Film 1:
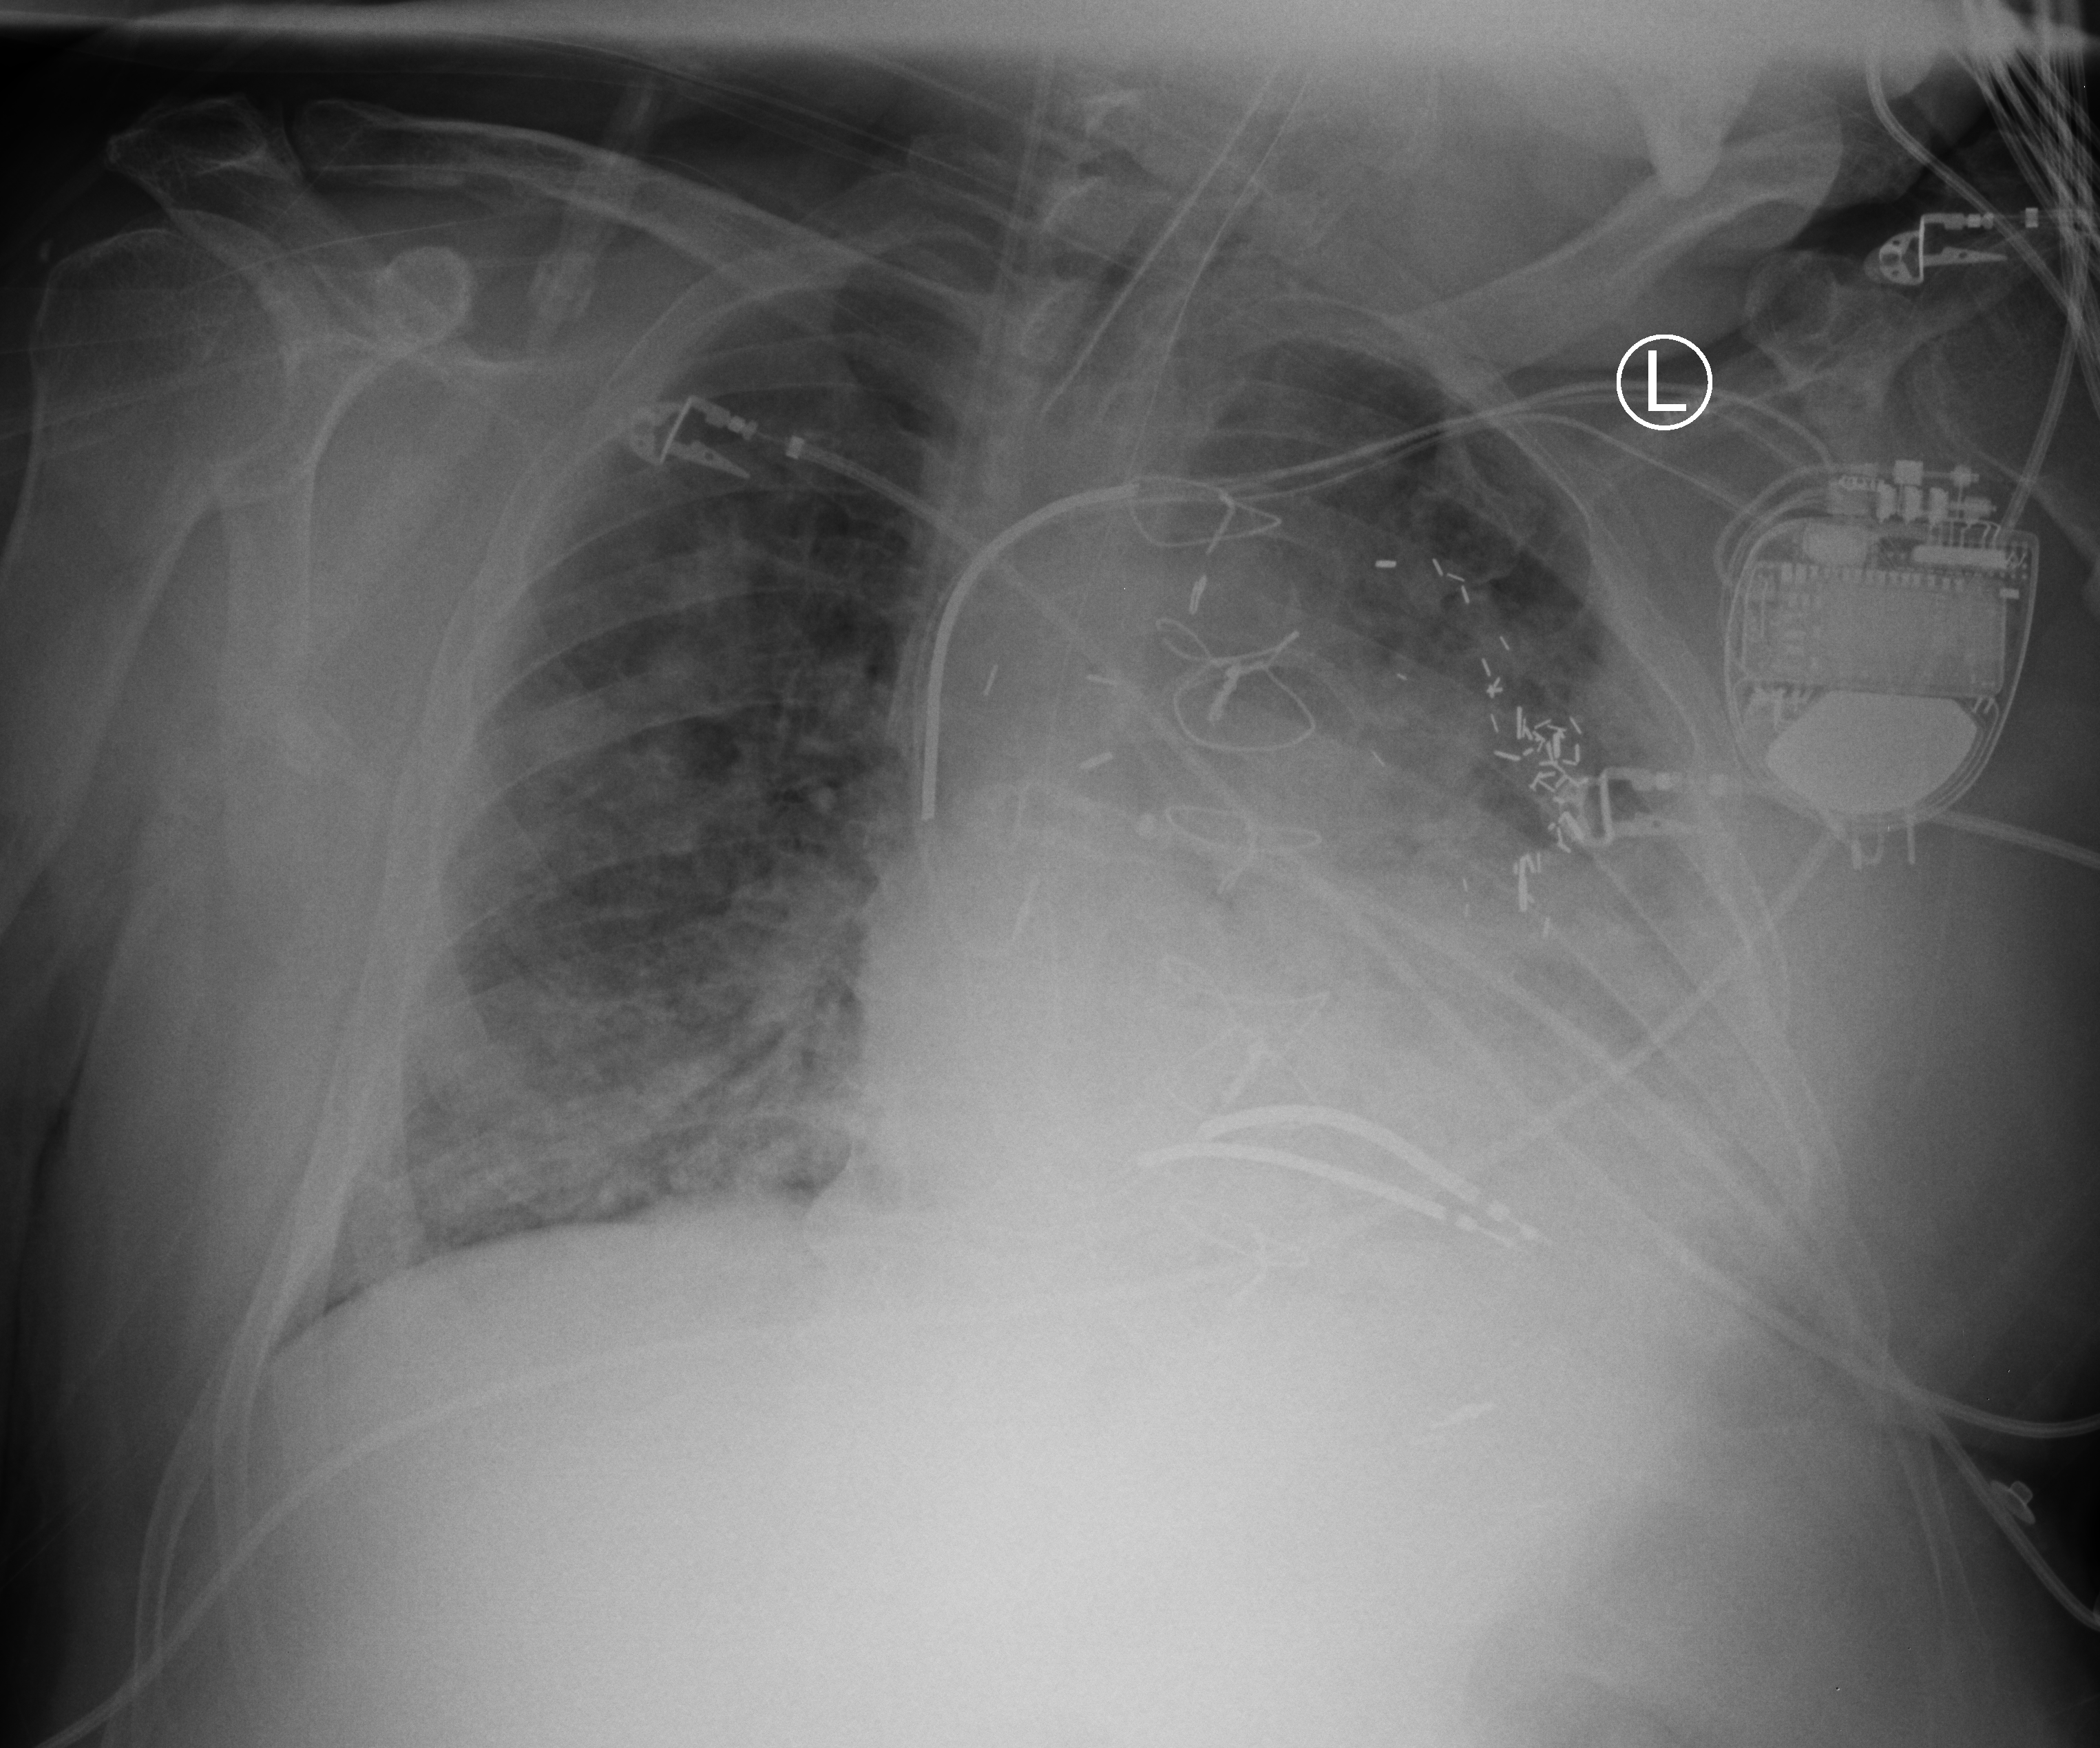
Frontal chest film.
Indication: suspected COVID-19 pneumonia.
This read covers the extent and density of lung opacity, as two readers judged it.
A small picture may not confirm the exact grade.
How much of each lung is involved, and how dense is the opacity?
Right lung: mixed opacity, mostly ground-glass, involving 51–100% (readers differ). Left lung: mixed opacity, mostly consolidation, involving 51–100% (readers differ).
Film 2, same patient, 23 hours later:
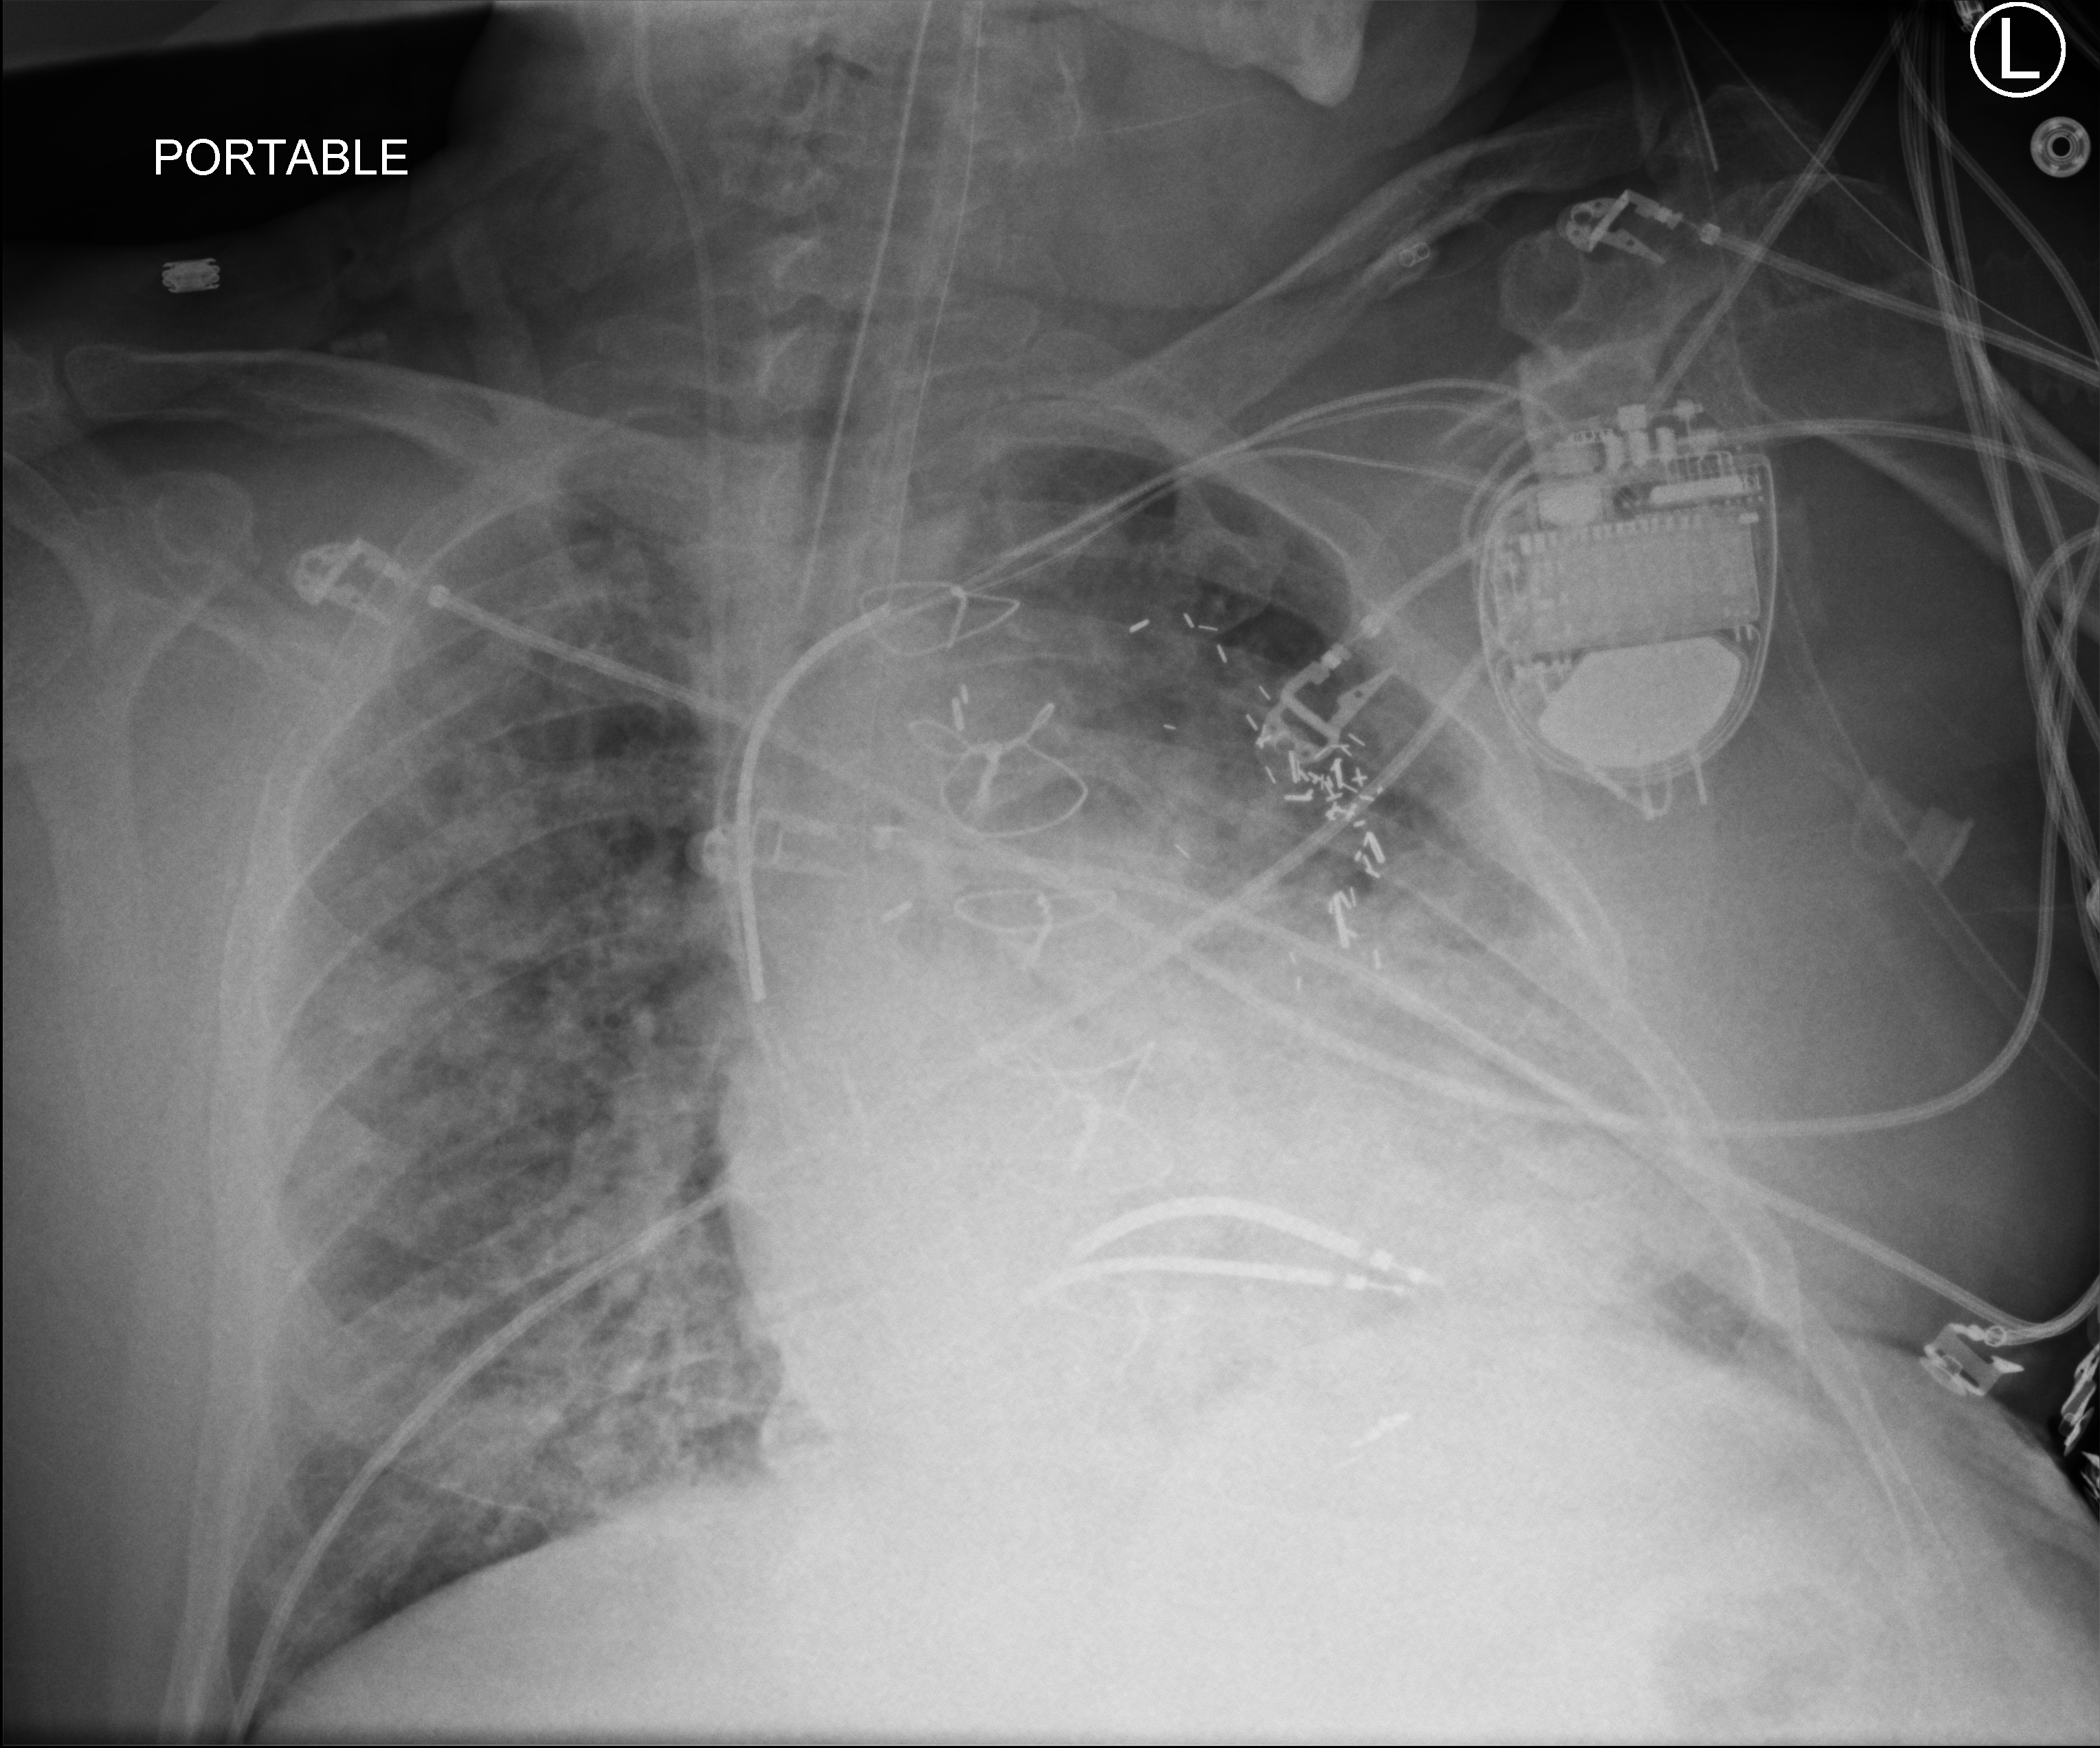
Right lung: mixed opacity, mostly ground-glass, involving over 75%. Left lung: mixed opacity, mostly consolidation, involving 51–100% (readers differ).
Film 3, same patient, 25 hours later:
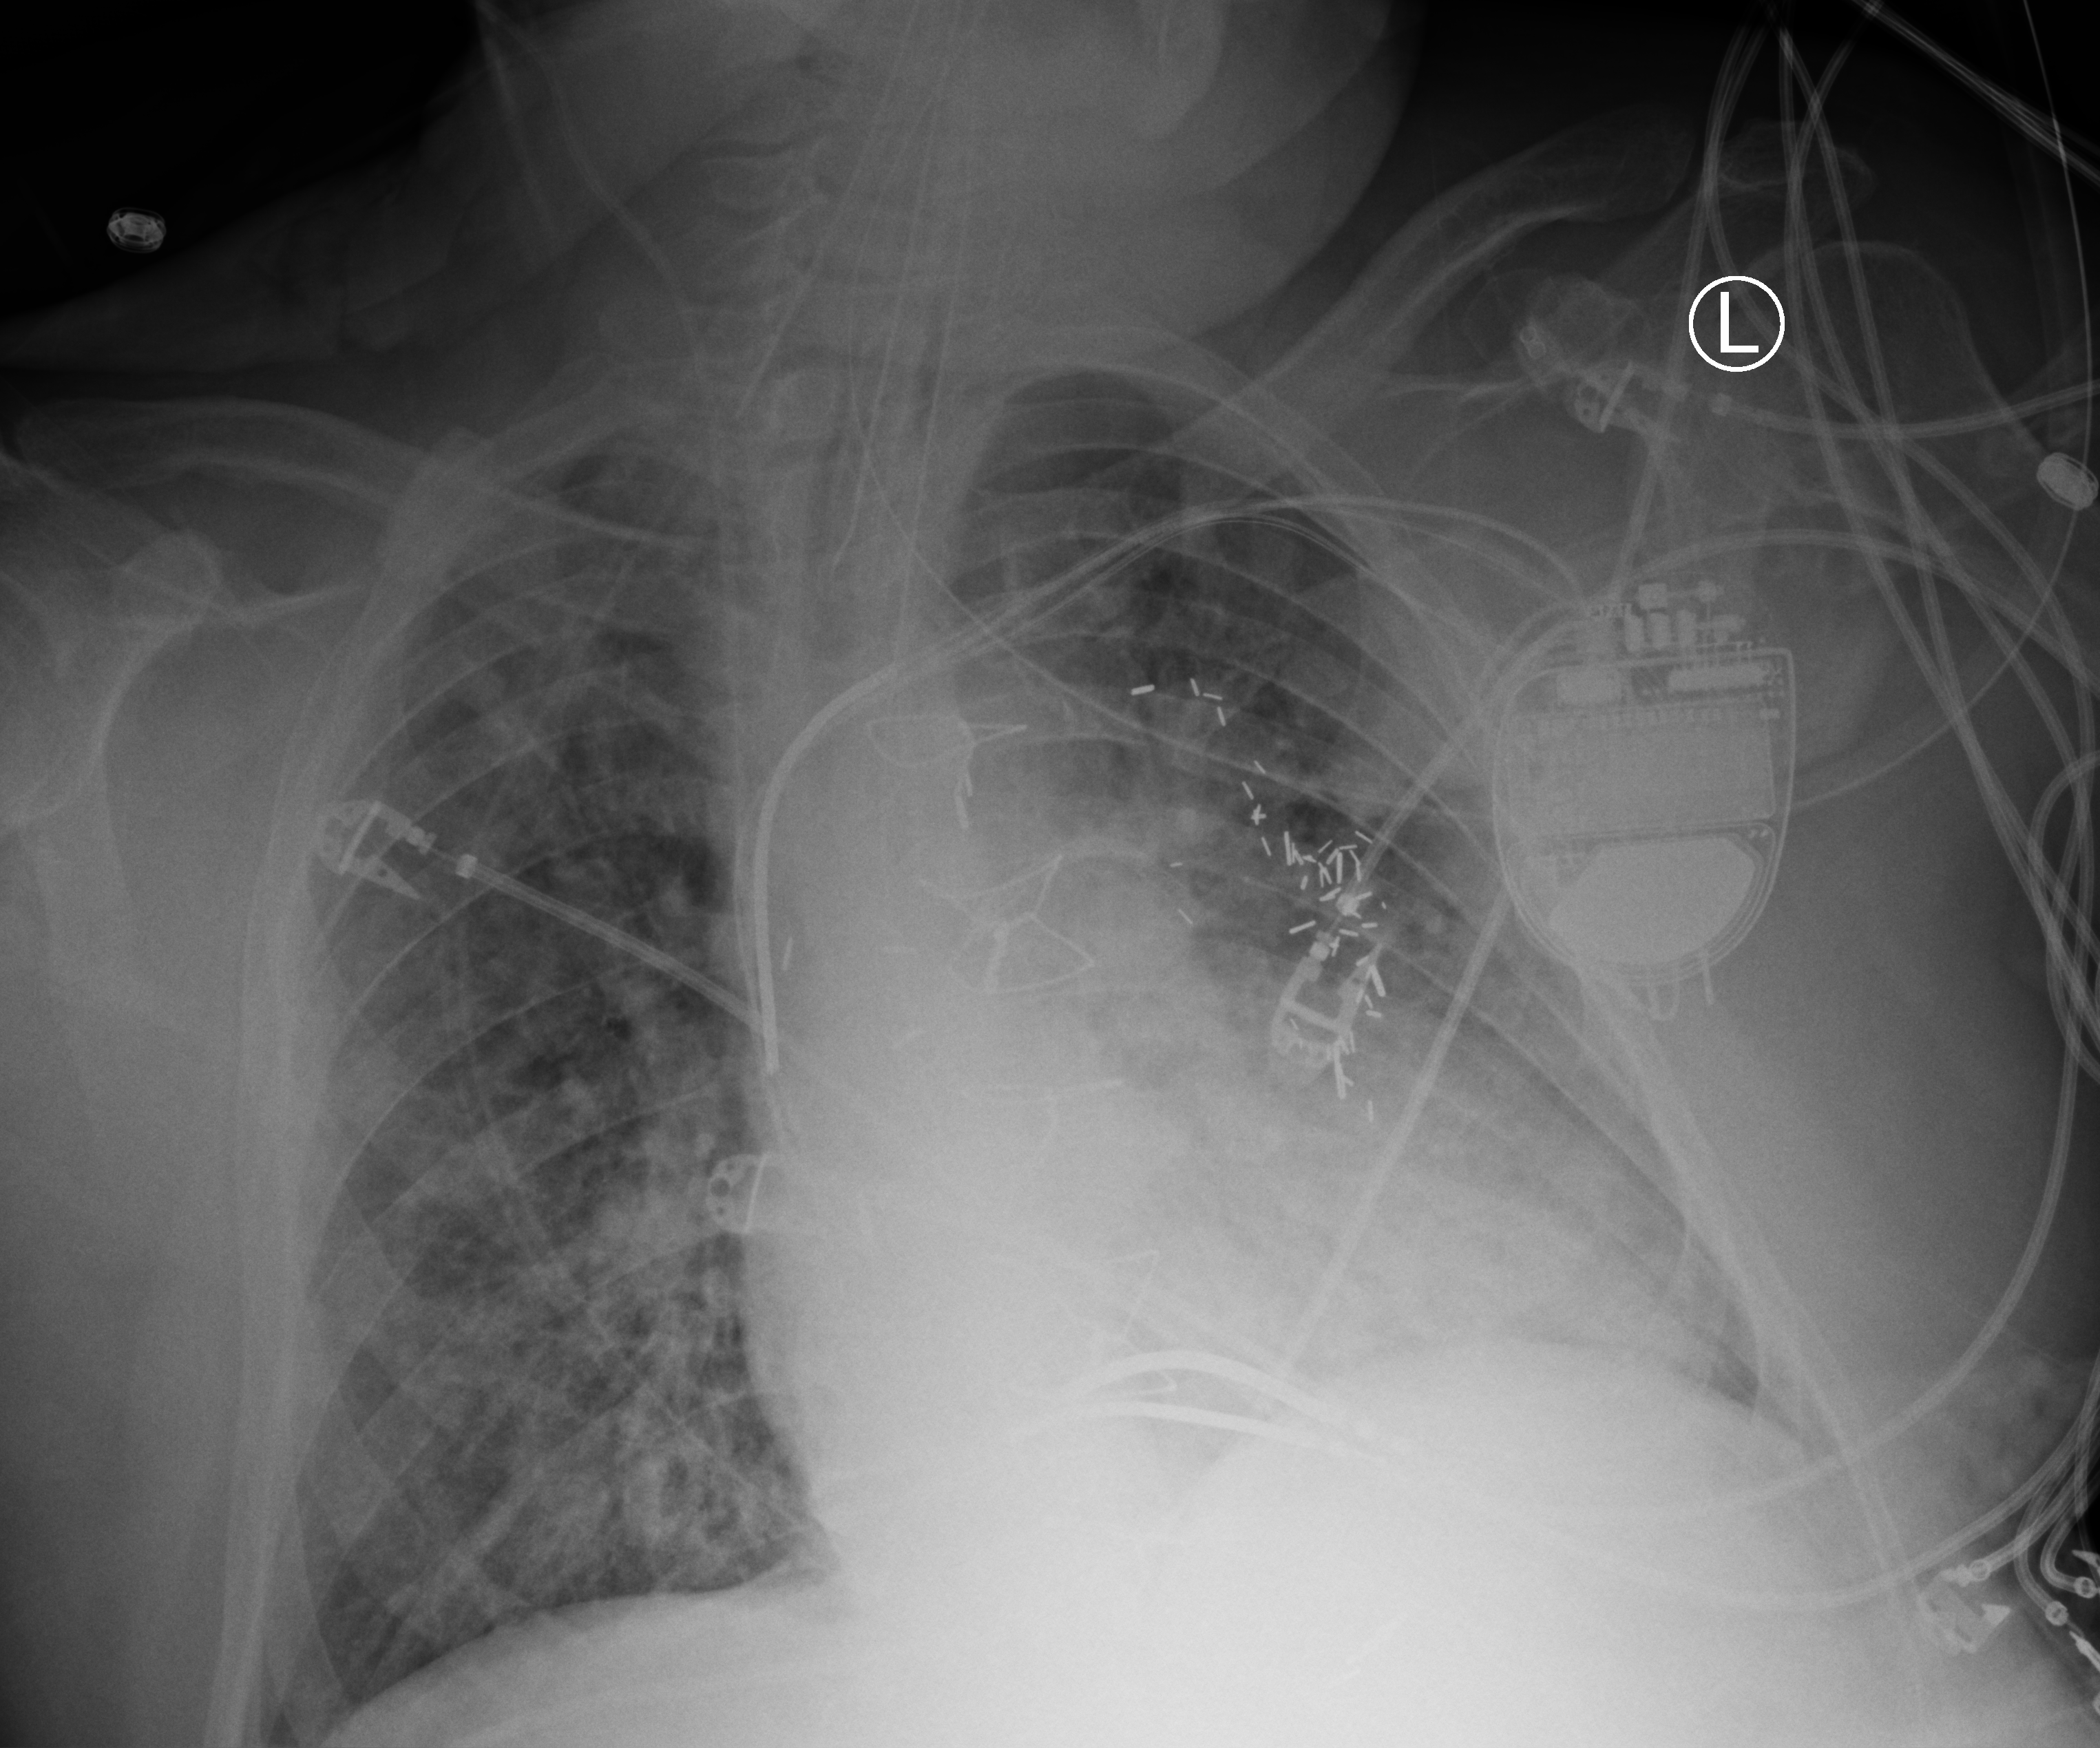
Right lung: one reader saw ground-glass opacity, involving over 75%; the other saw mixed opacity, mostly ground-glass, involving over 75%. Left lung: one reader saw ground-glass opacity, involving 51–75%; the other saw mixed opacity, mostly ground-glass, involving over 75%.
Mean total extent rose from 7 of 8 on the first film to 7.5 on the last.